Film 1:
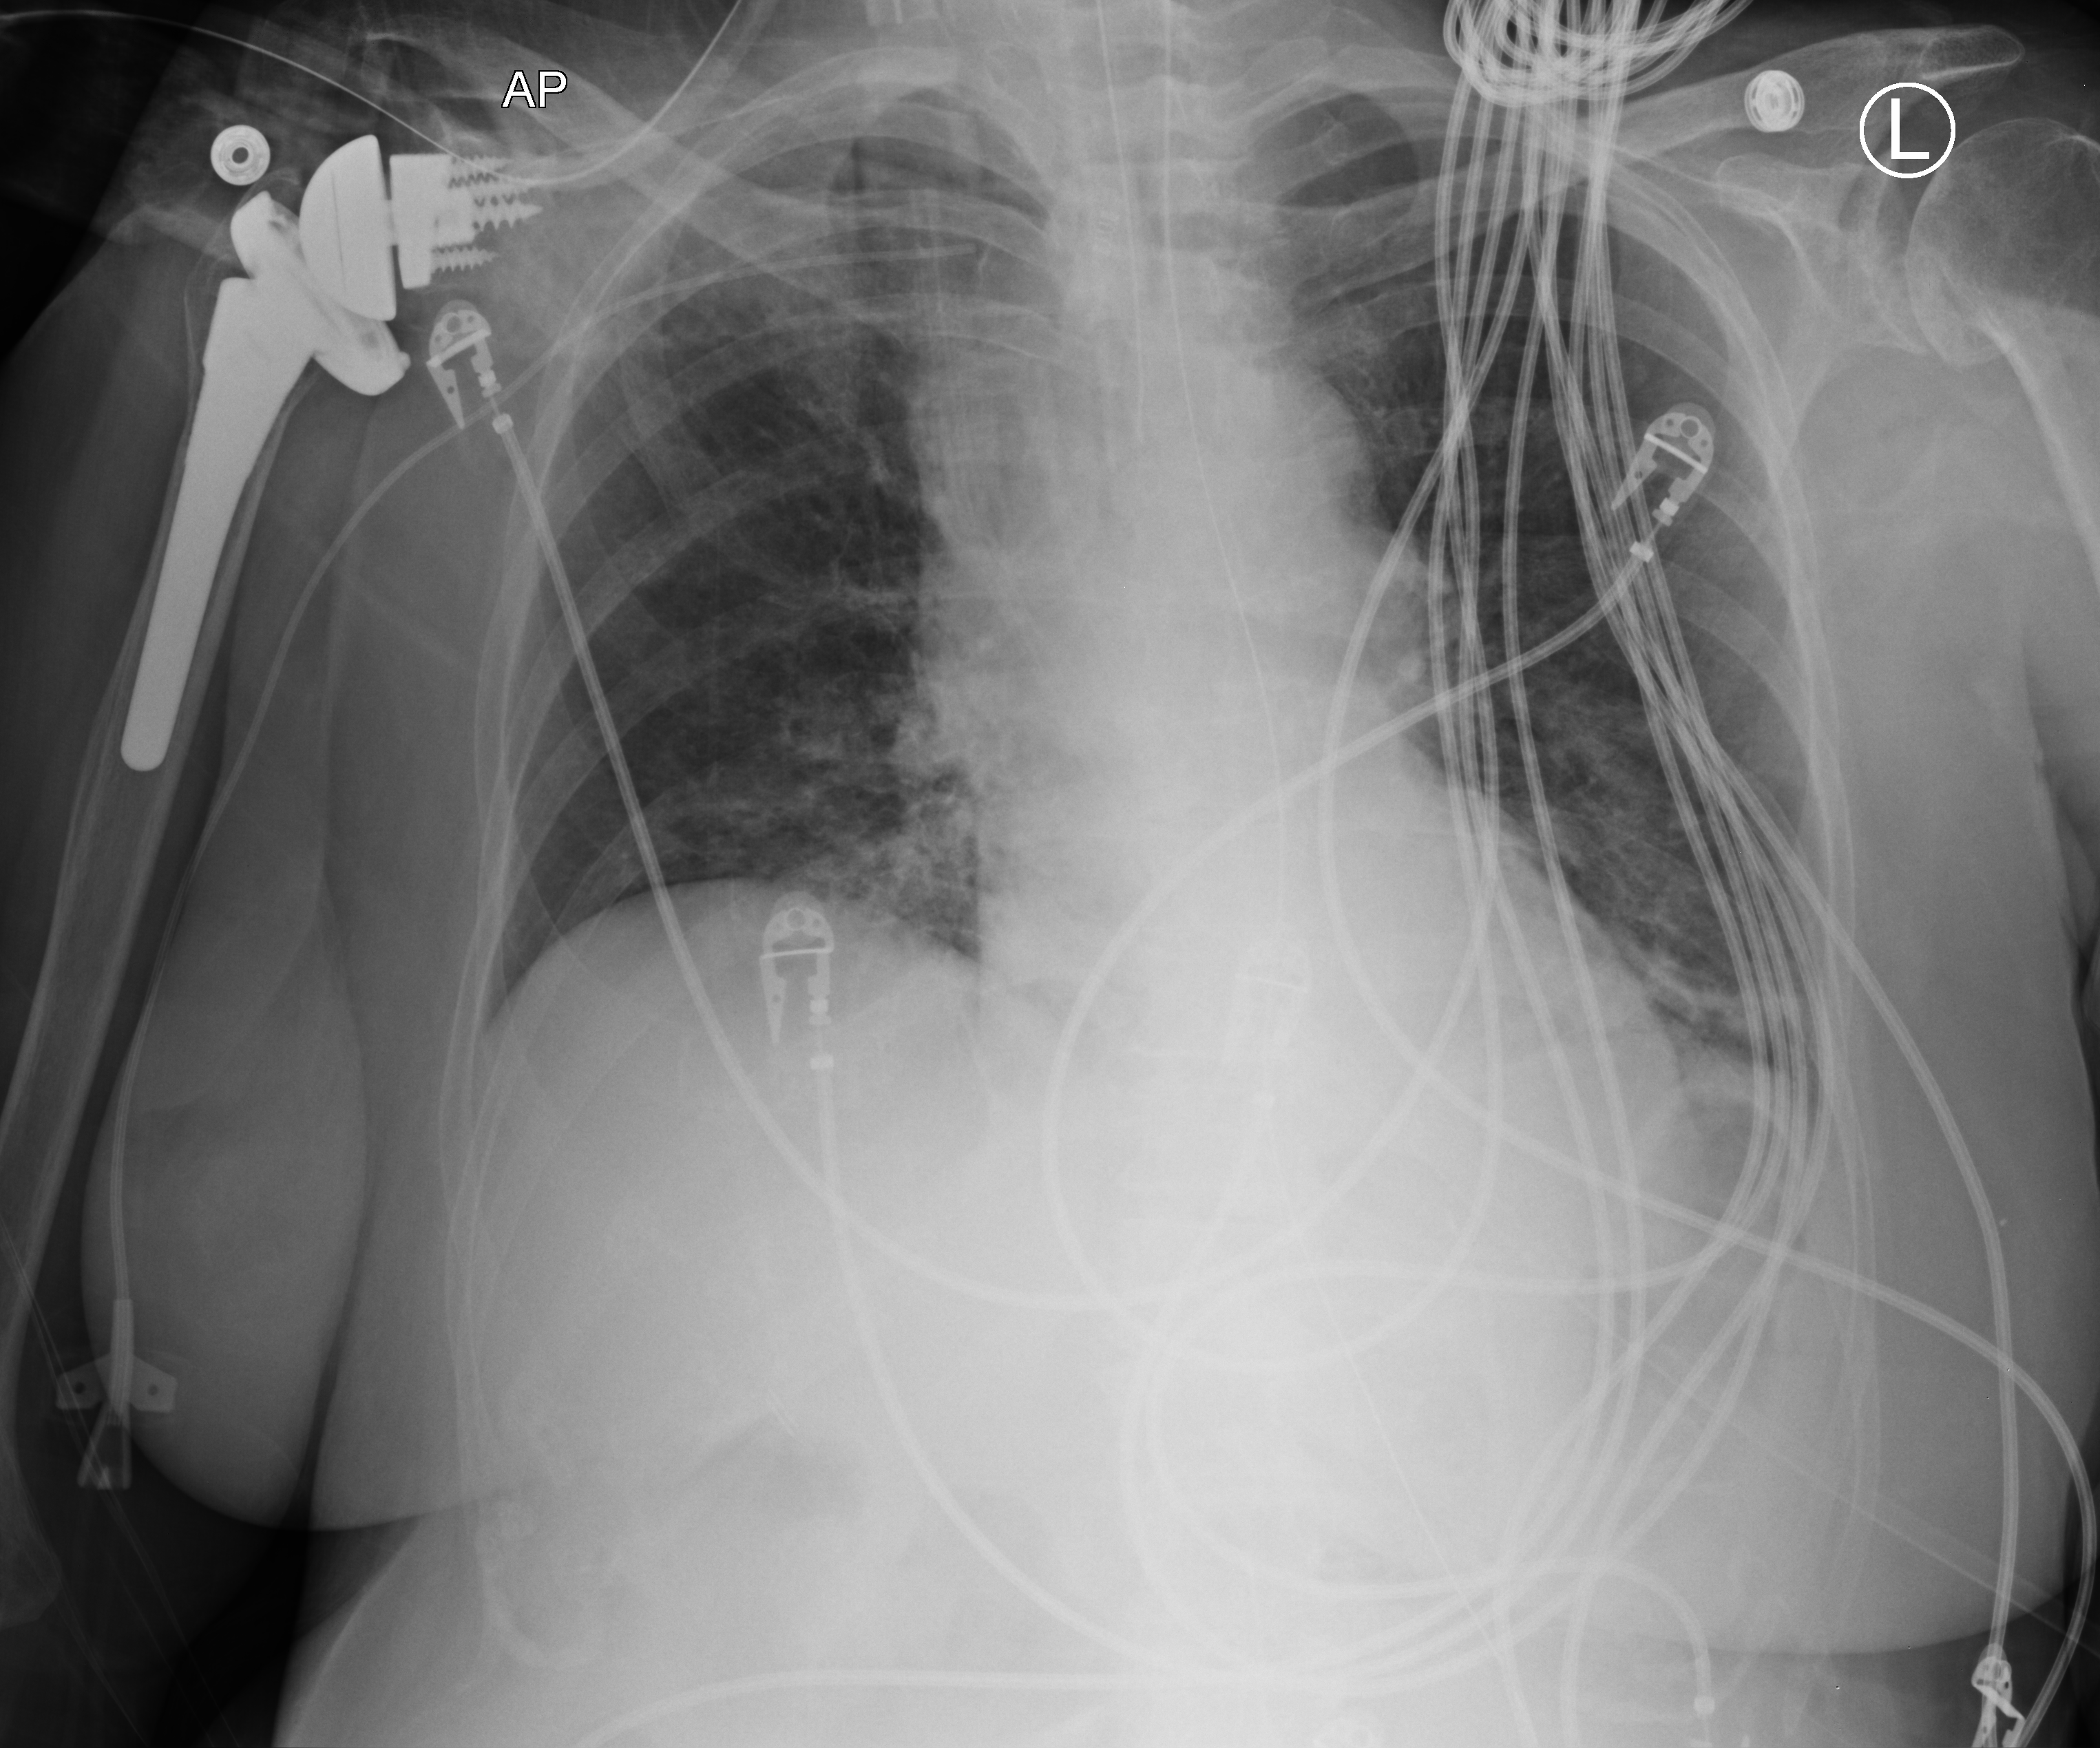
Chest X-ray, frontal view.
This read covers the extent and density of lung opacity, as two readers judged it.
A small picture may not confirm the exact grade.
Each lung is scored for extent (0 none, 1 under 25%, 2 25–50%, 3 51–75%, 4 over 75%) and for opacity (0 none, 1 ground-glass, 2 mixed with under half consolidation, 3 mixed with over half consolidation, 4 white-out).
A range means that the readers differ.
Right lung extent 1, opacity 1–2; left lung extent 1, opacity 1–2. Mean totals: extent 2 of 8, opacity 3 of 8.
Note: bibasilar airspace disease.
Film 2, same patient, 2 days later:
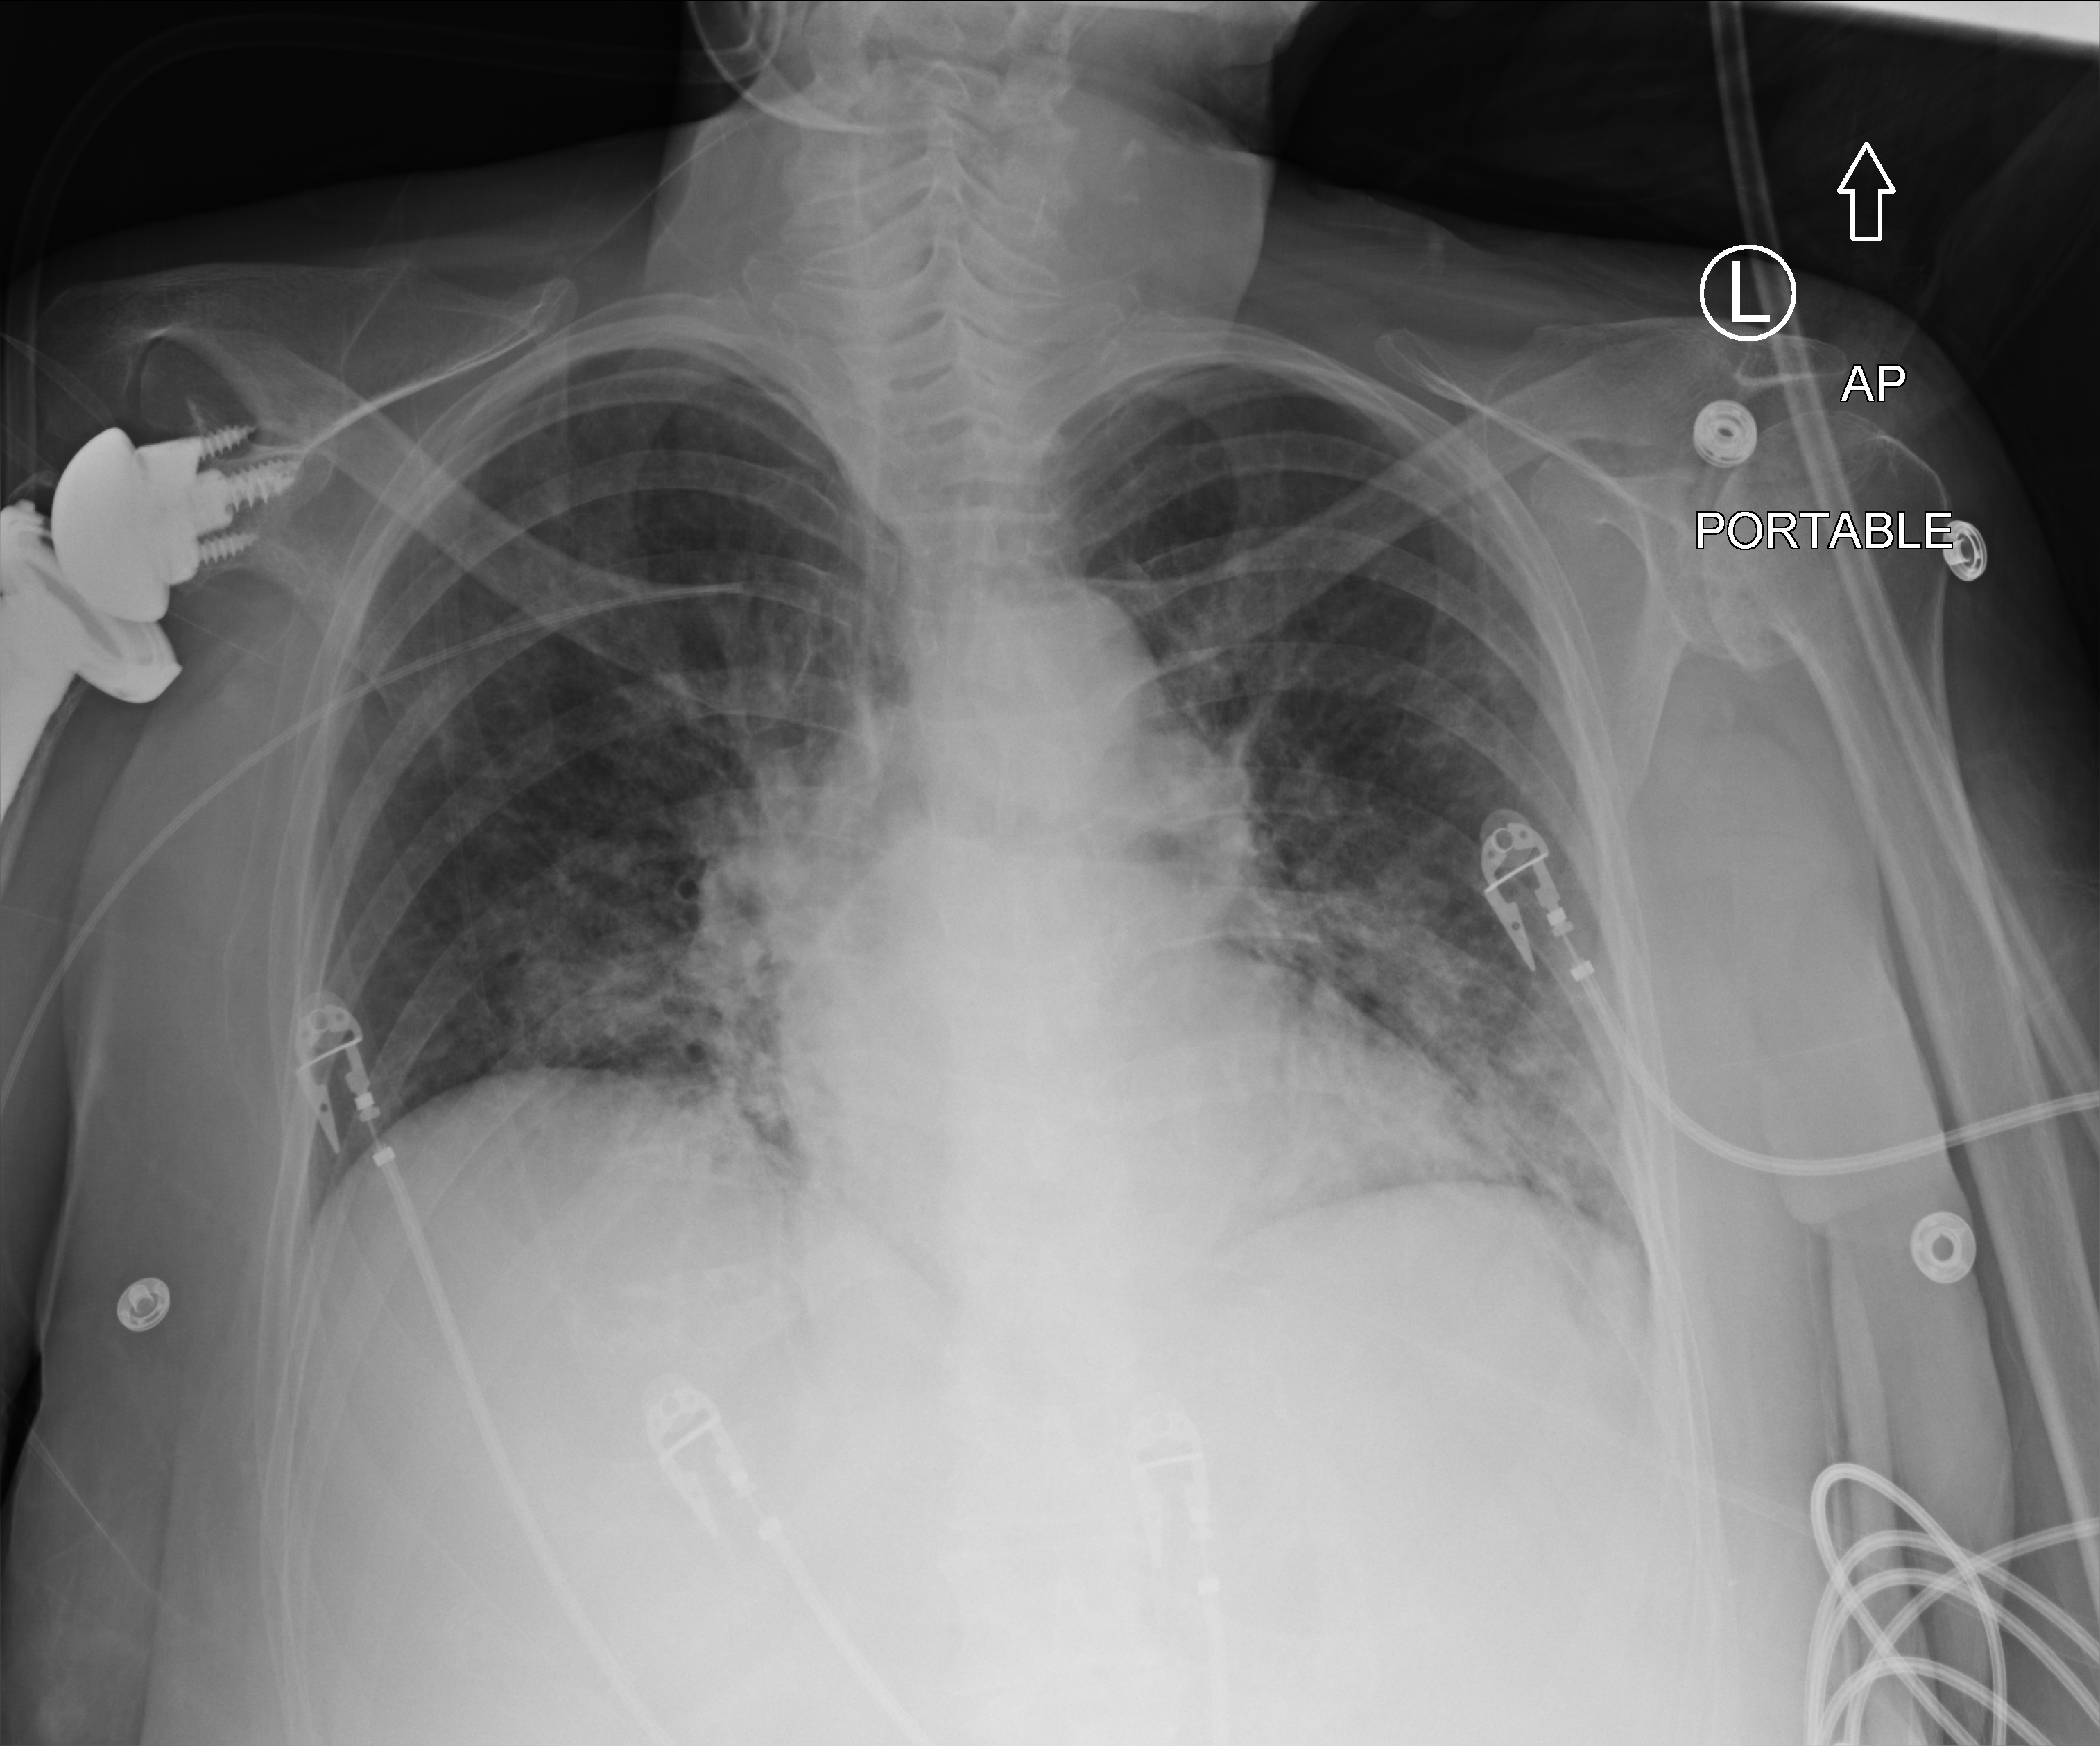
Right lung extent 1, opacity 1–2; left lung extent 1–2, opacity 2. Mean totals: extent 2.5 of 8, opacity 3.5 of 8.
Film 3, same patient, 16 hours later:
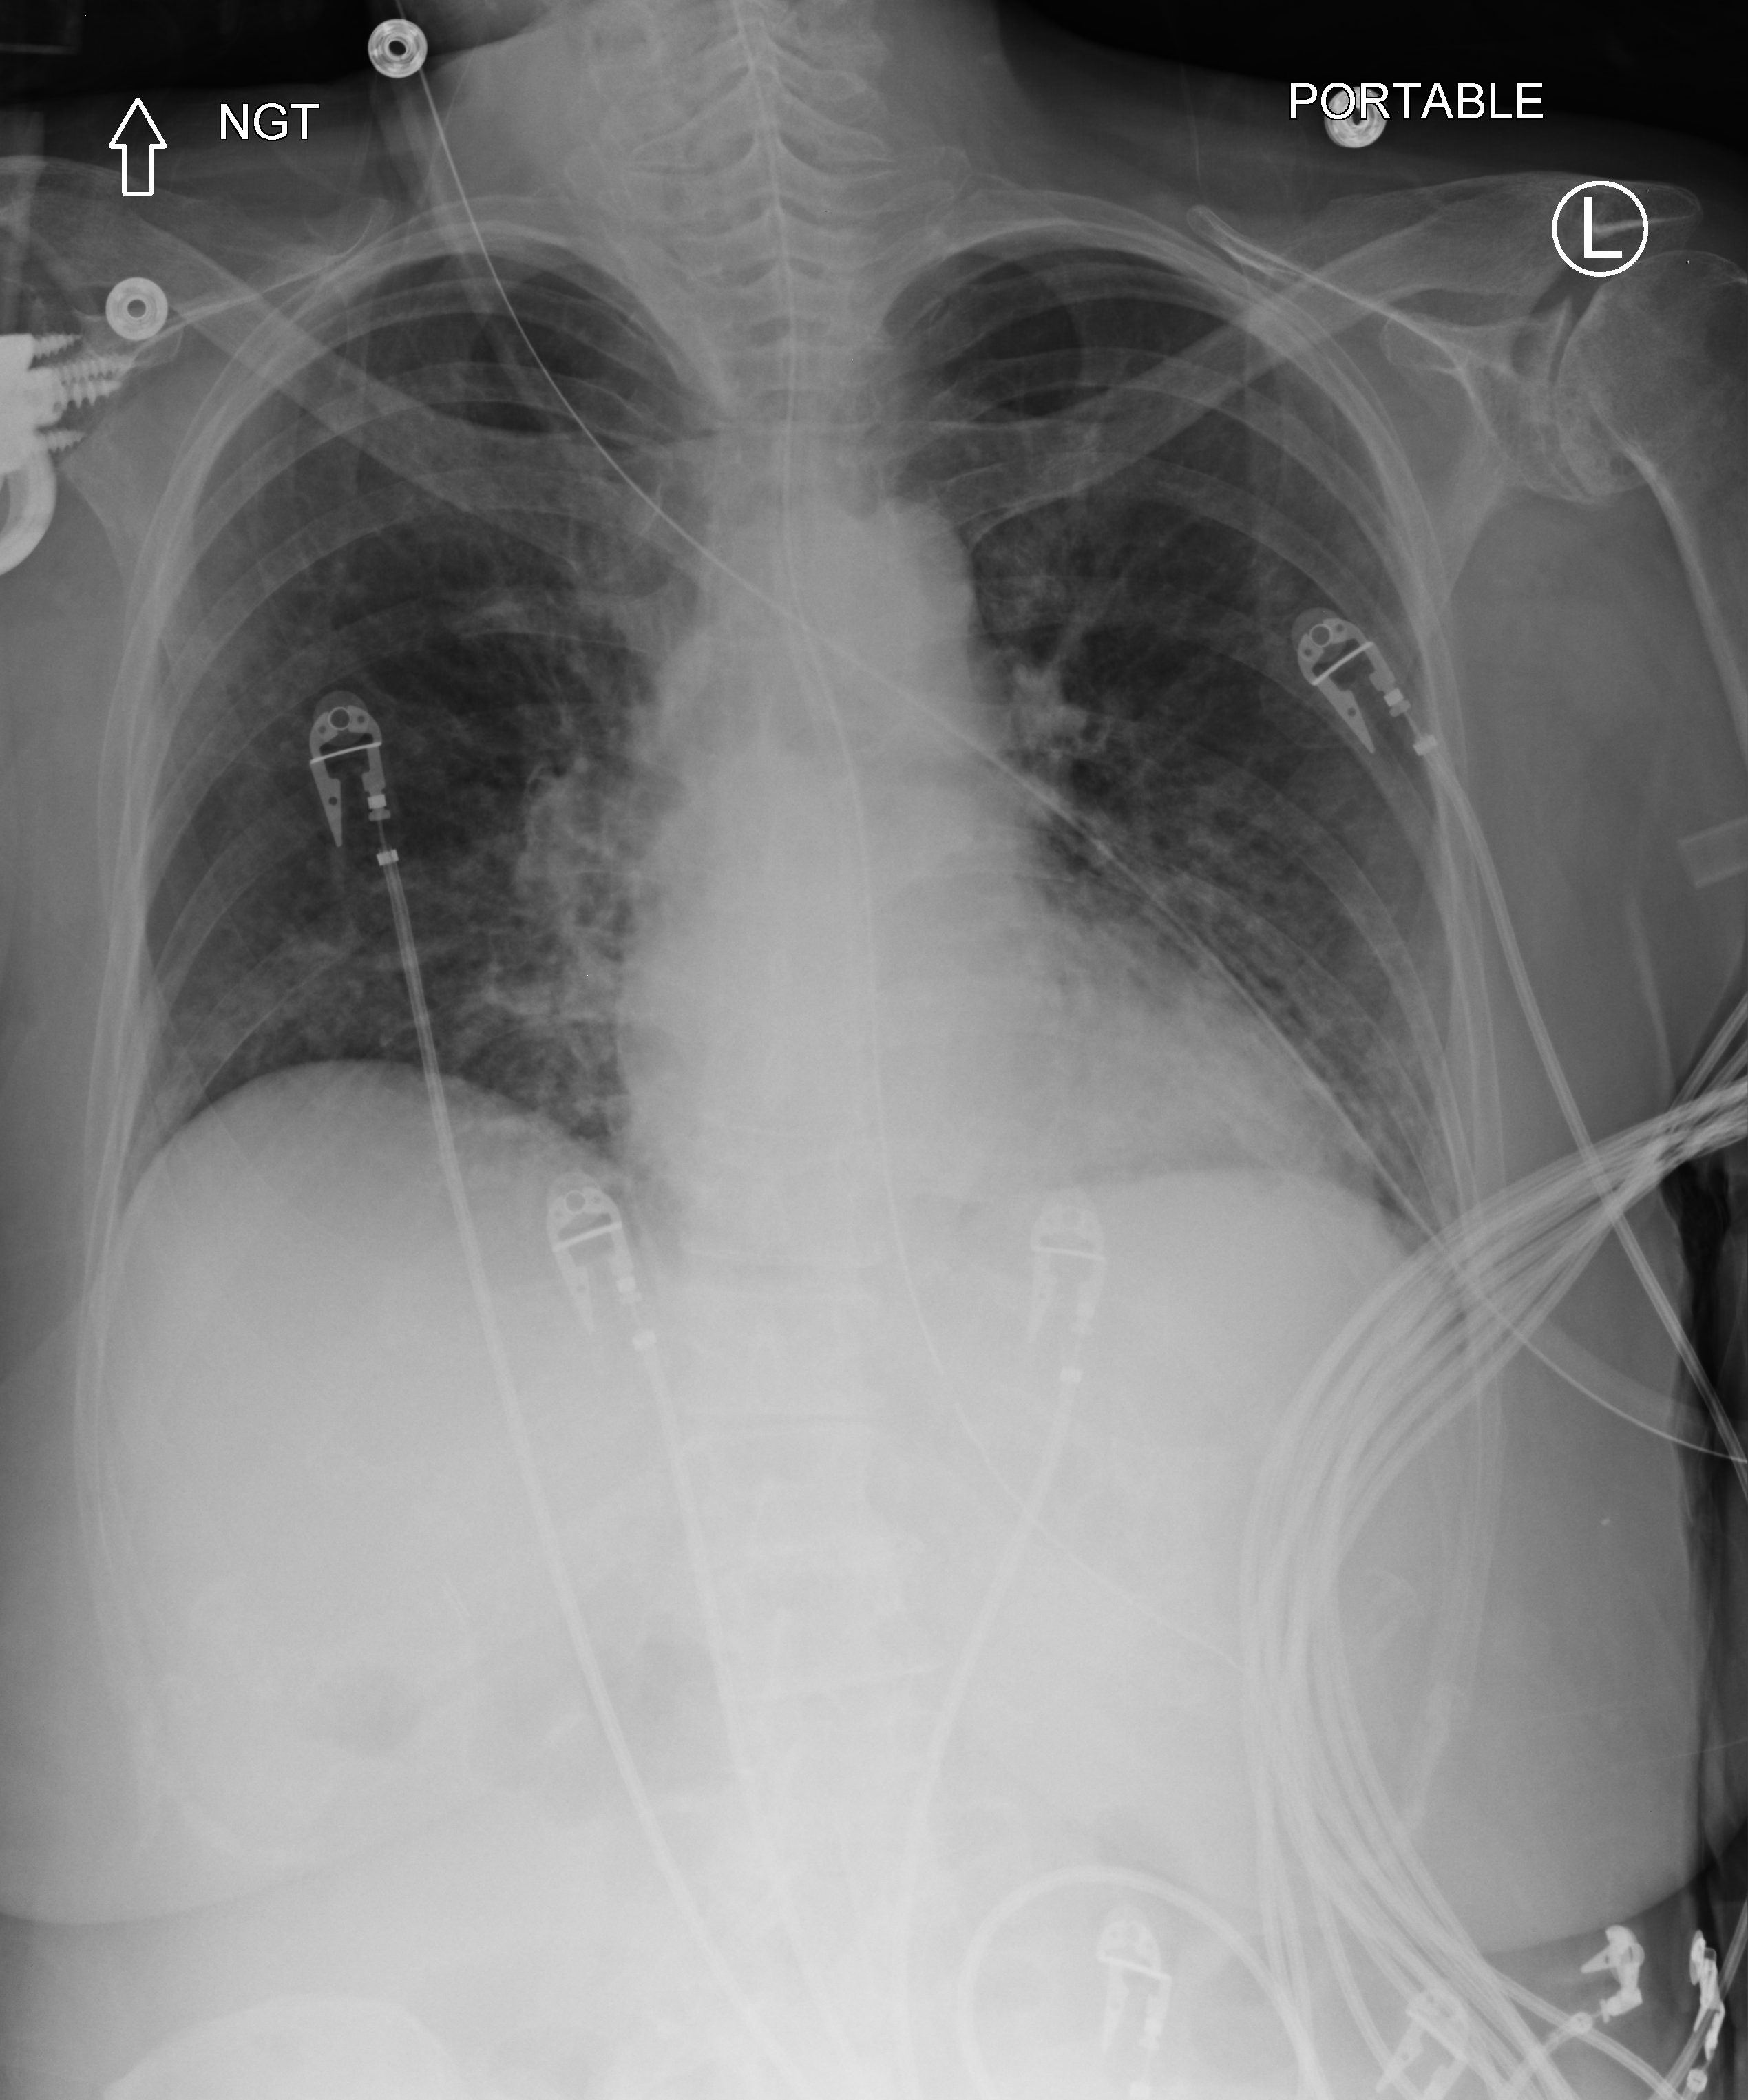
Right lung extent 1, opacity 1–2; left lung extent 1–2, opacity 1–2. Mean totals: extent 2.5 of 8, opacity 3 of 8.
From the first film to the last, mean total extent rose from 2 to 2.5 of 8.